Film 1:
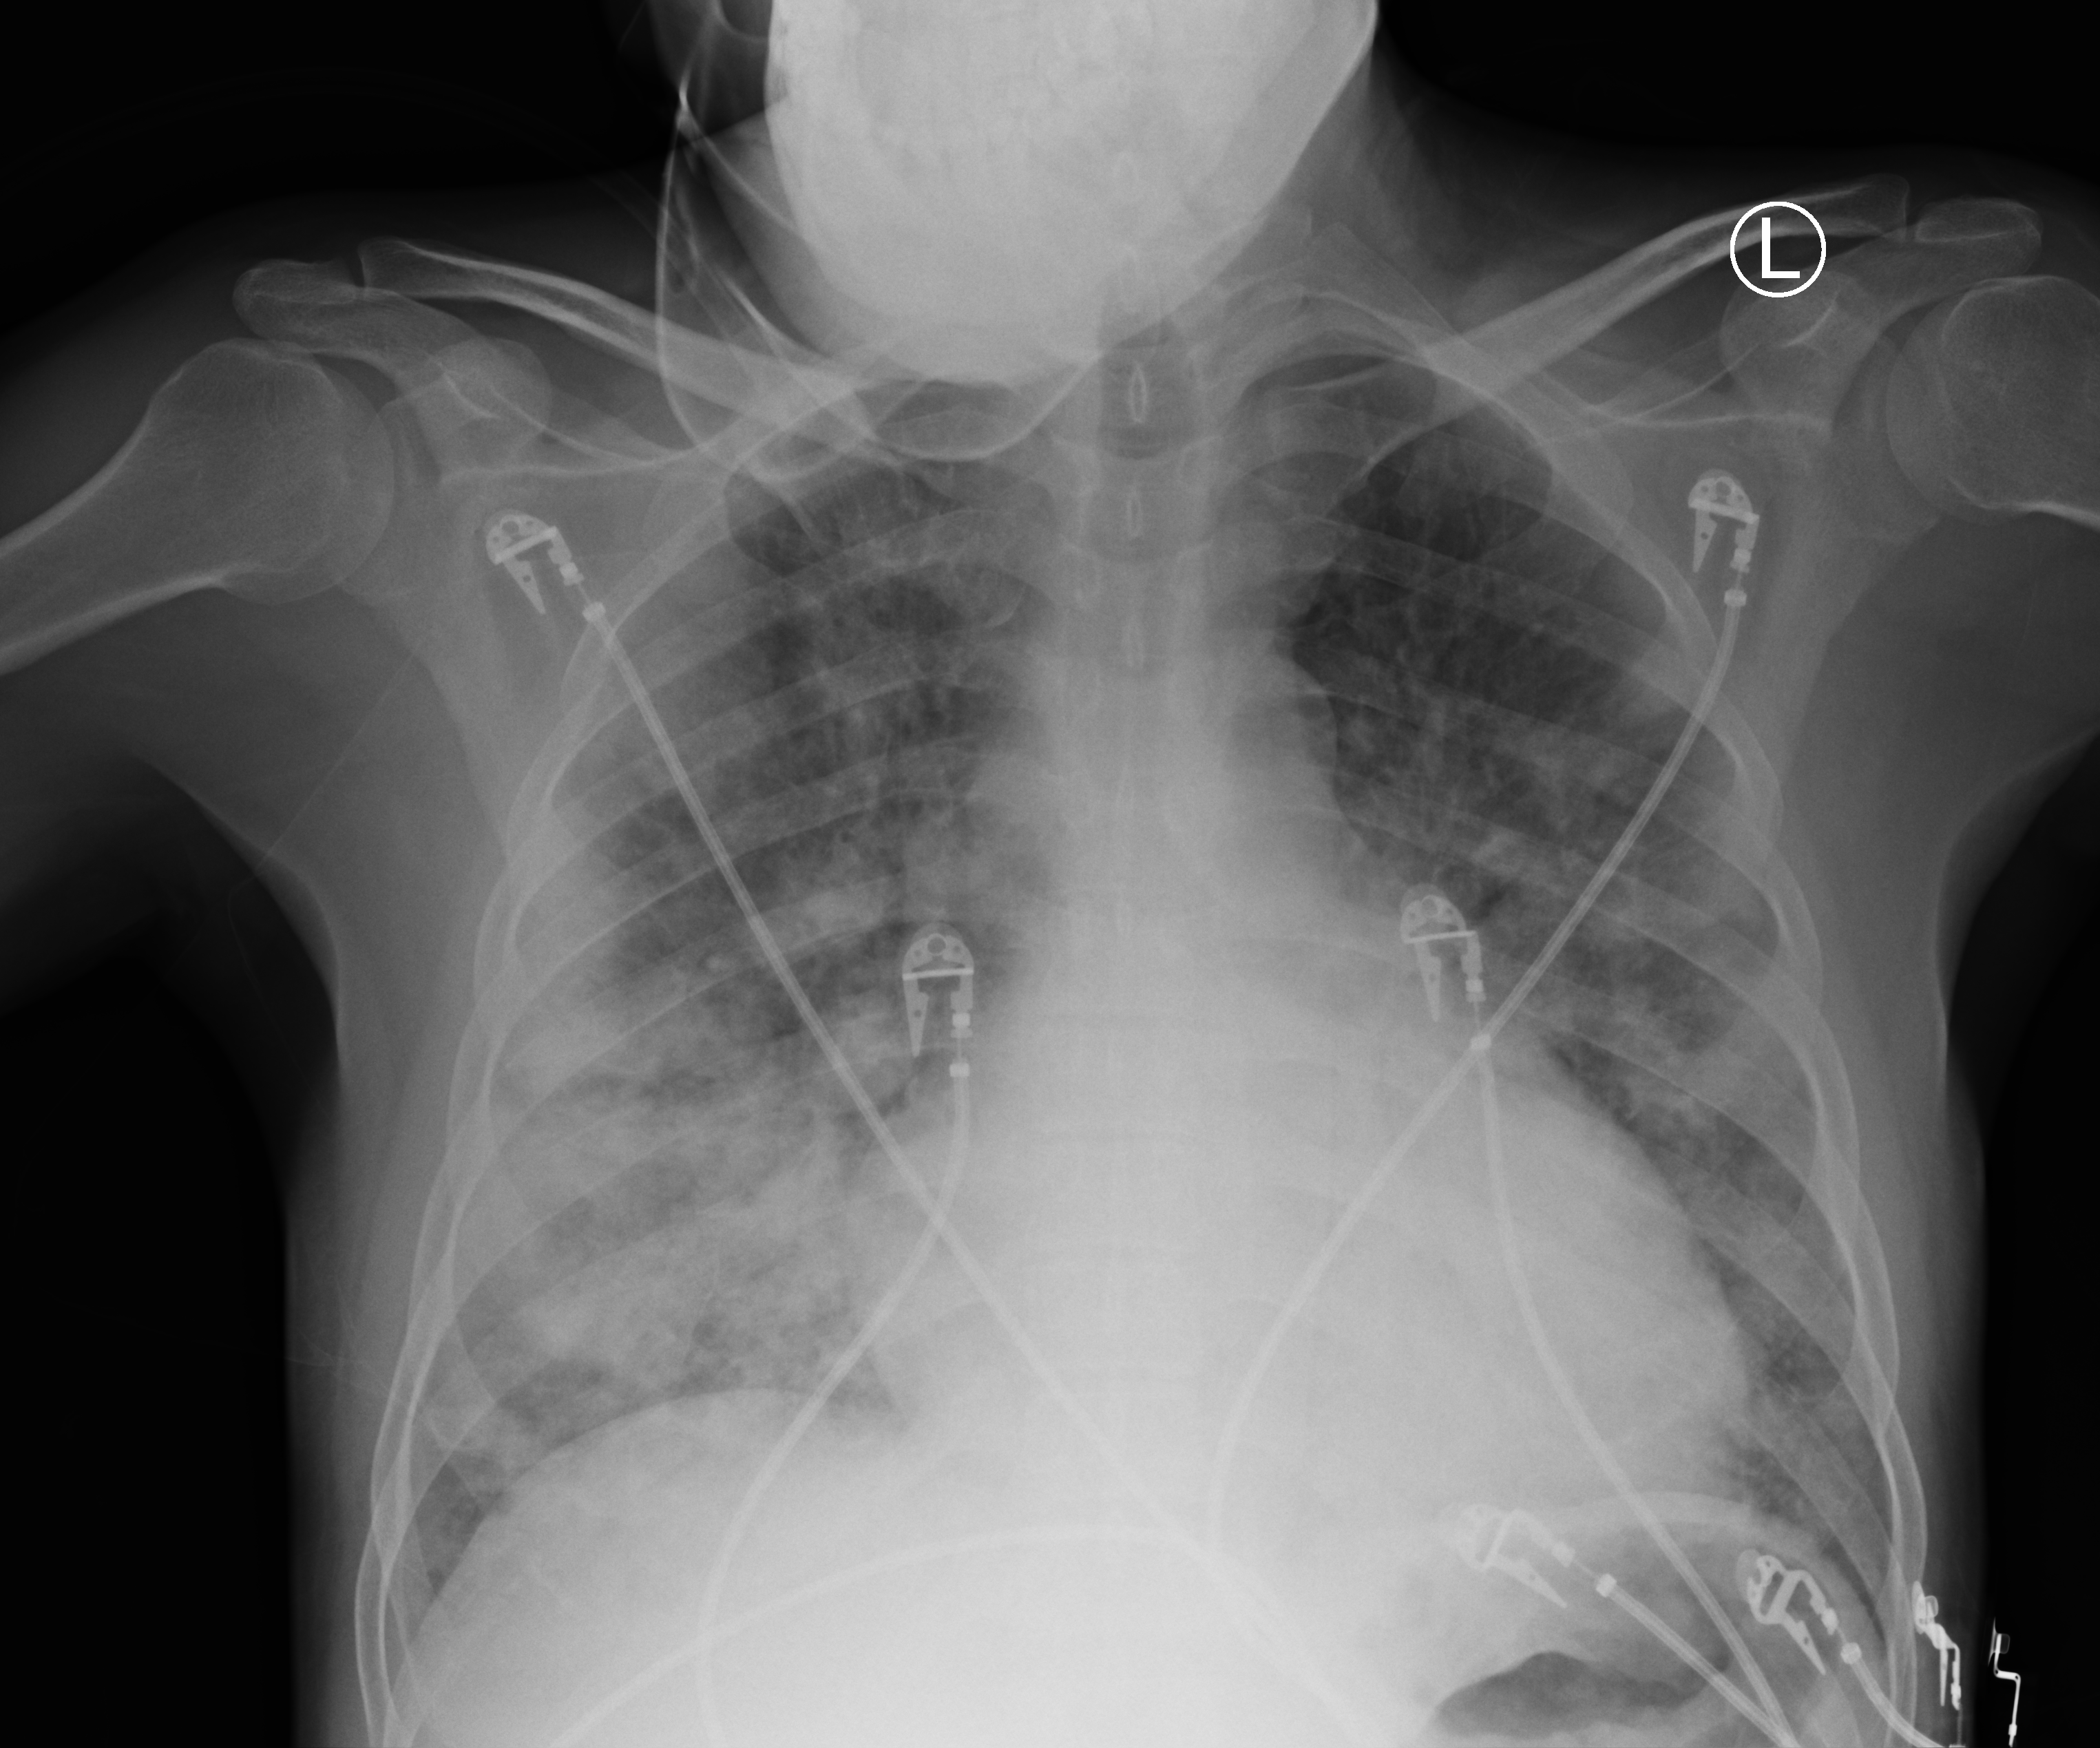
Chest X-ray, frontal view.
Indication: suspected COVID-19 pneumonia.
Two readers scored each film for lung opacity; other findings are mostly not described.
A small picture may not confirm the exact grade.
Right lung: mixed opacity, mostly consolidation, involving 51–100% (readers differ). Left lung: mixed opacity, mostly ground-glass, involving 51–75%.
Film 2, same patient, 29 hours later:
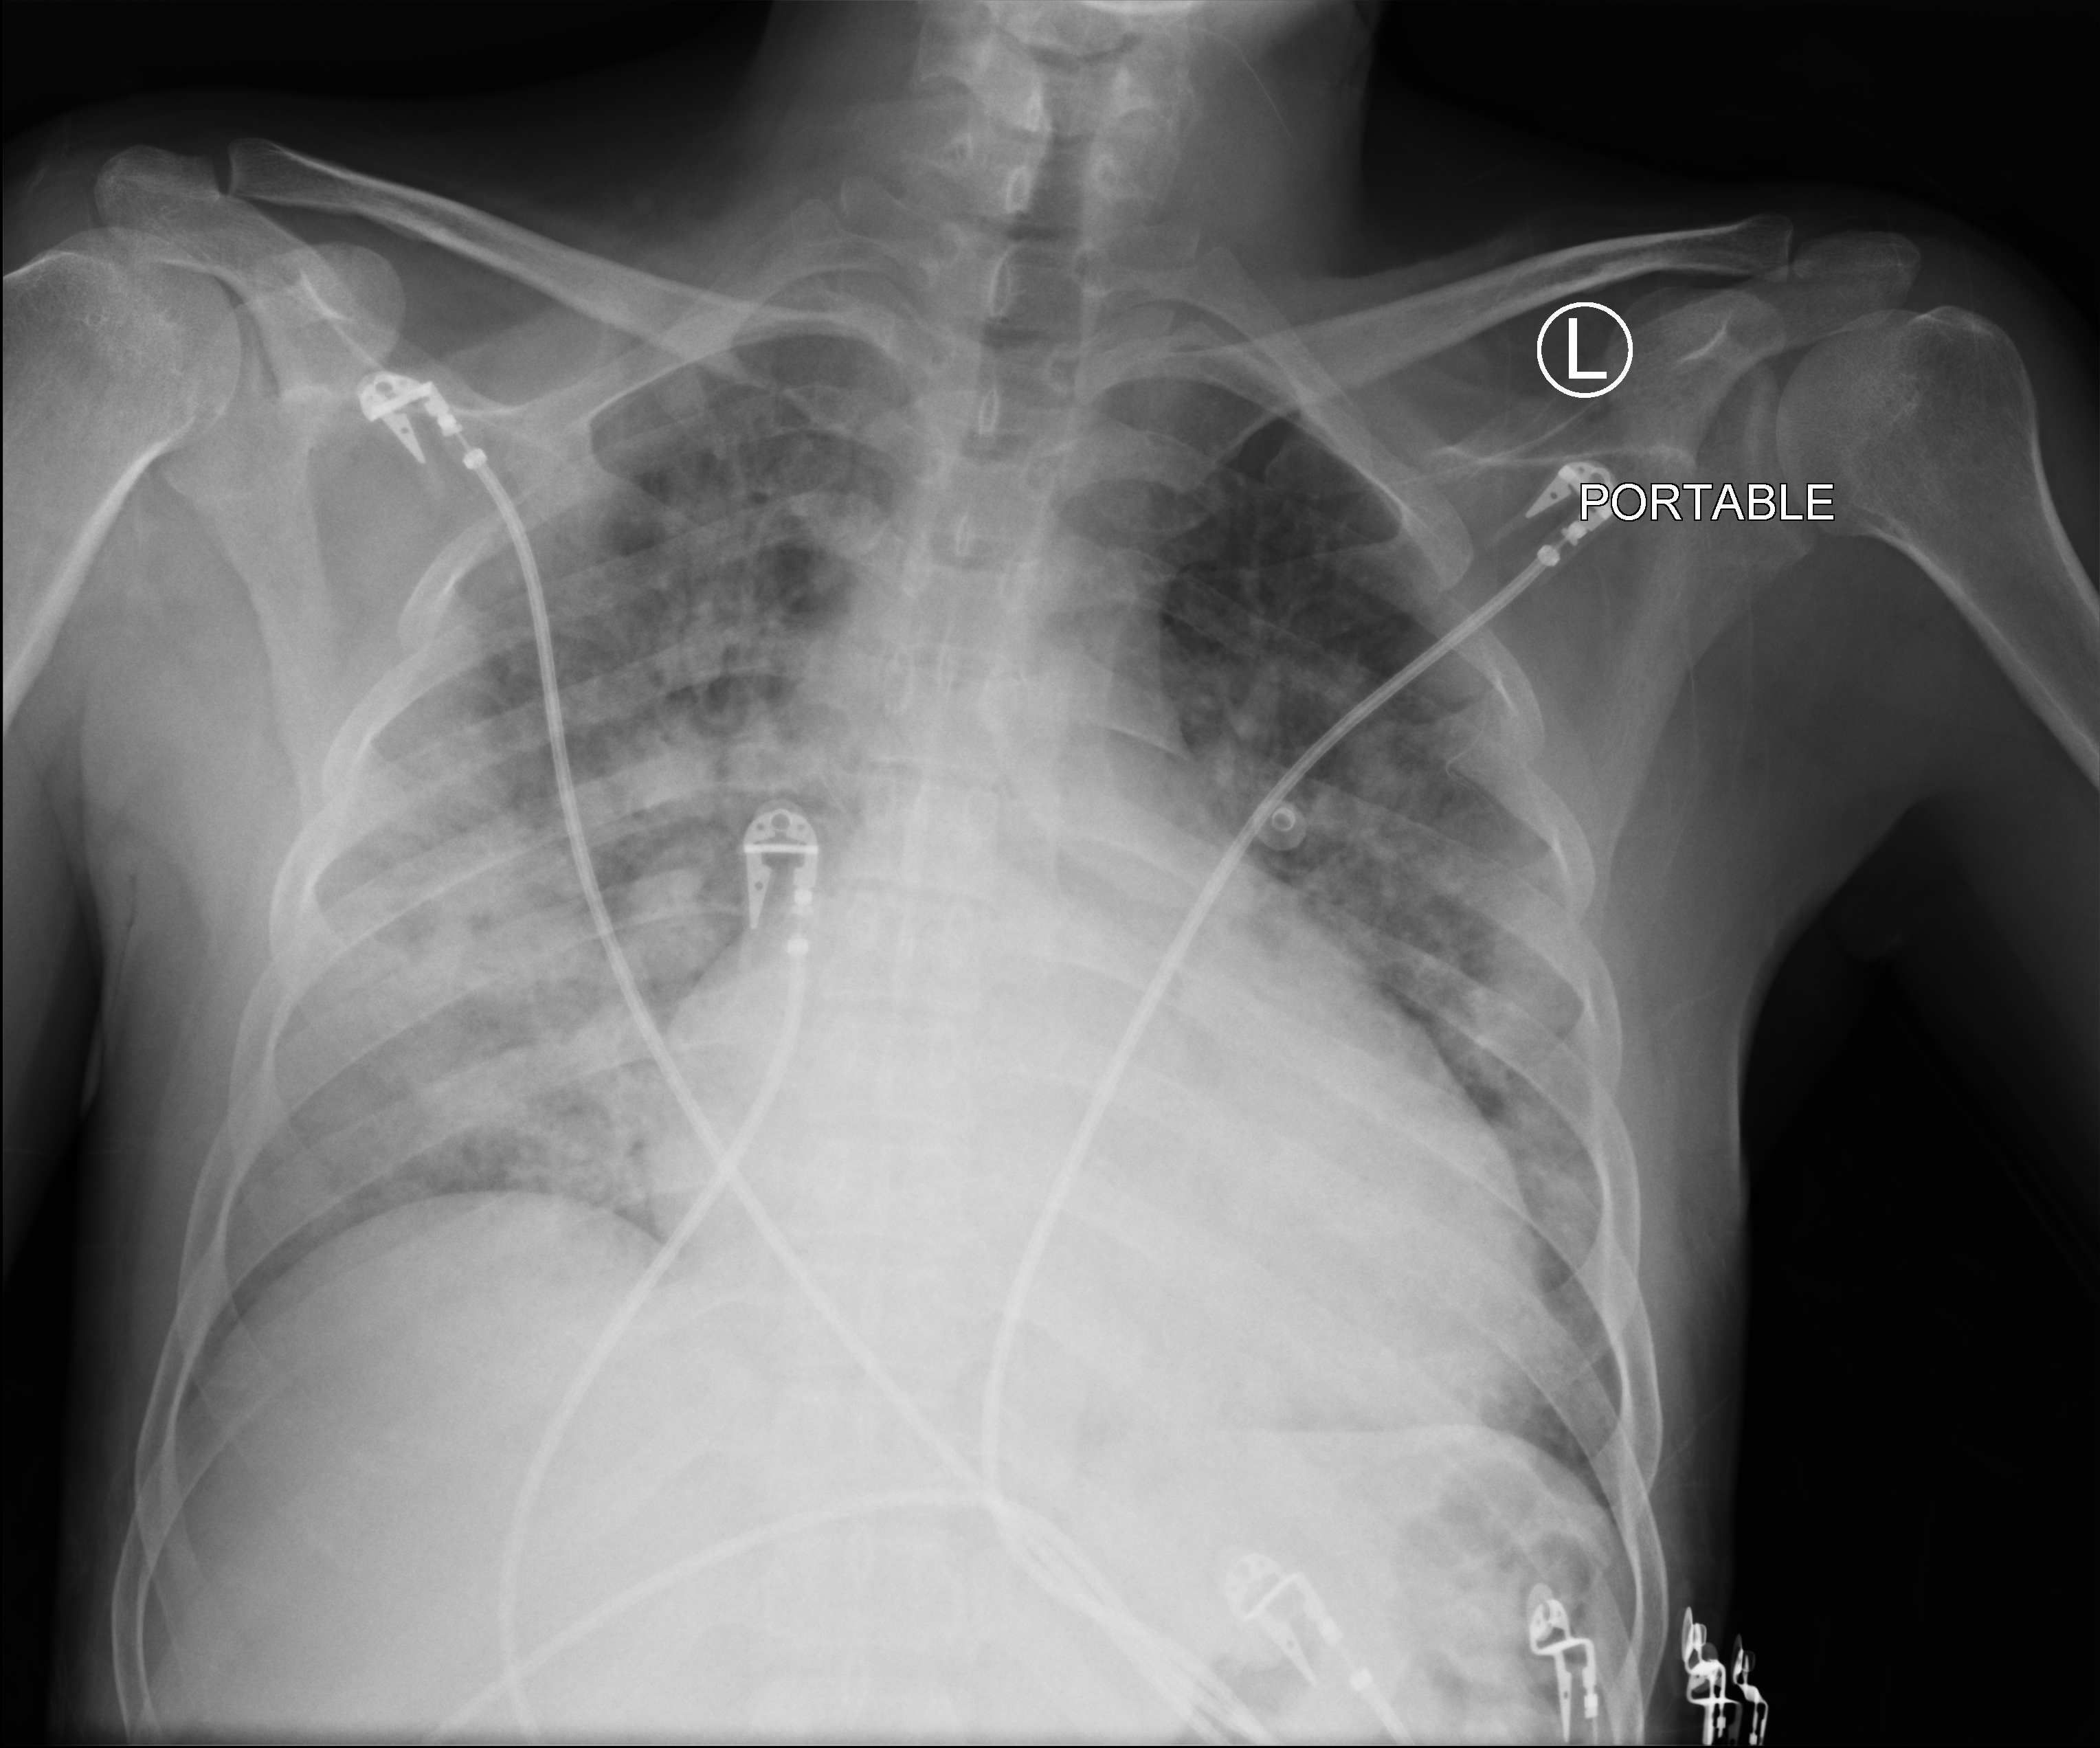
Right lung: mixed opacity, mostly consolidation, involving 51–100% (readers differ). Left lung: mixed opacity, mostly ground-glass, involving 51–75%.
The first and last films have the same mean total extent, 6.5 of 8.